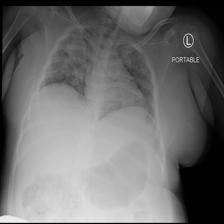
Frontal chest radiograph.
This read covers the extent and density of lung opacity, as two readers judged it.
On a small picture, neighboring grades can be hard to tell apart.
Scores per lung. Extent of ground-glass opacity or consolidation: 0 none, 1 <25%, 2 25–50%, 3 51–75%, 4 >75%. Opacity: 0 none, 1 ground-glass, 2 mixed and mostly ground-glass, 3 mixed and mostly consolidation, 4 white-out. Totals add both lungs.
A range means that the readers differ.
Right lung extent 3–4, opacity 3; left lung extent 3–4, opacity 2. Mean totals: extent 7 of 8, opacity 5 of 8.